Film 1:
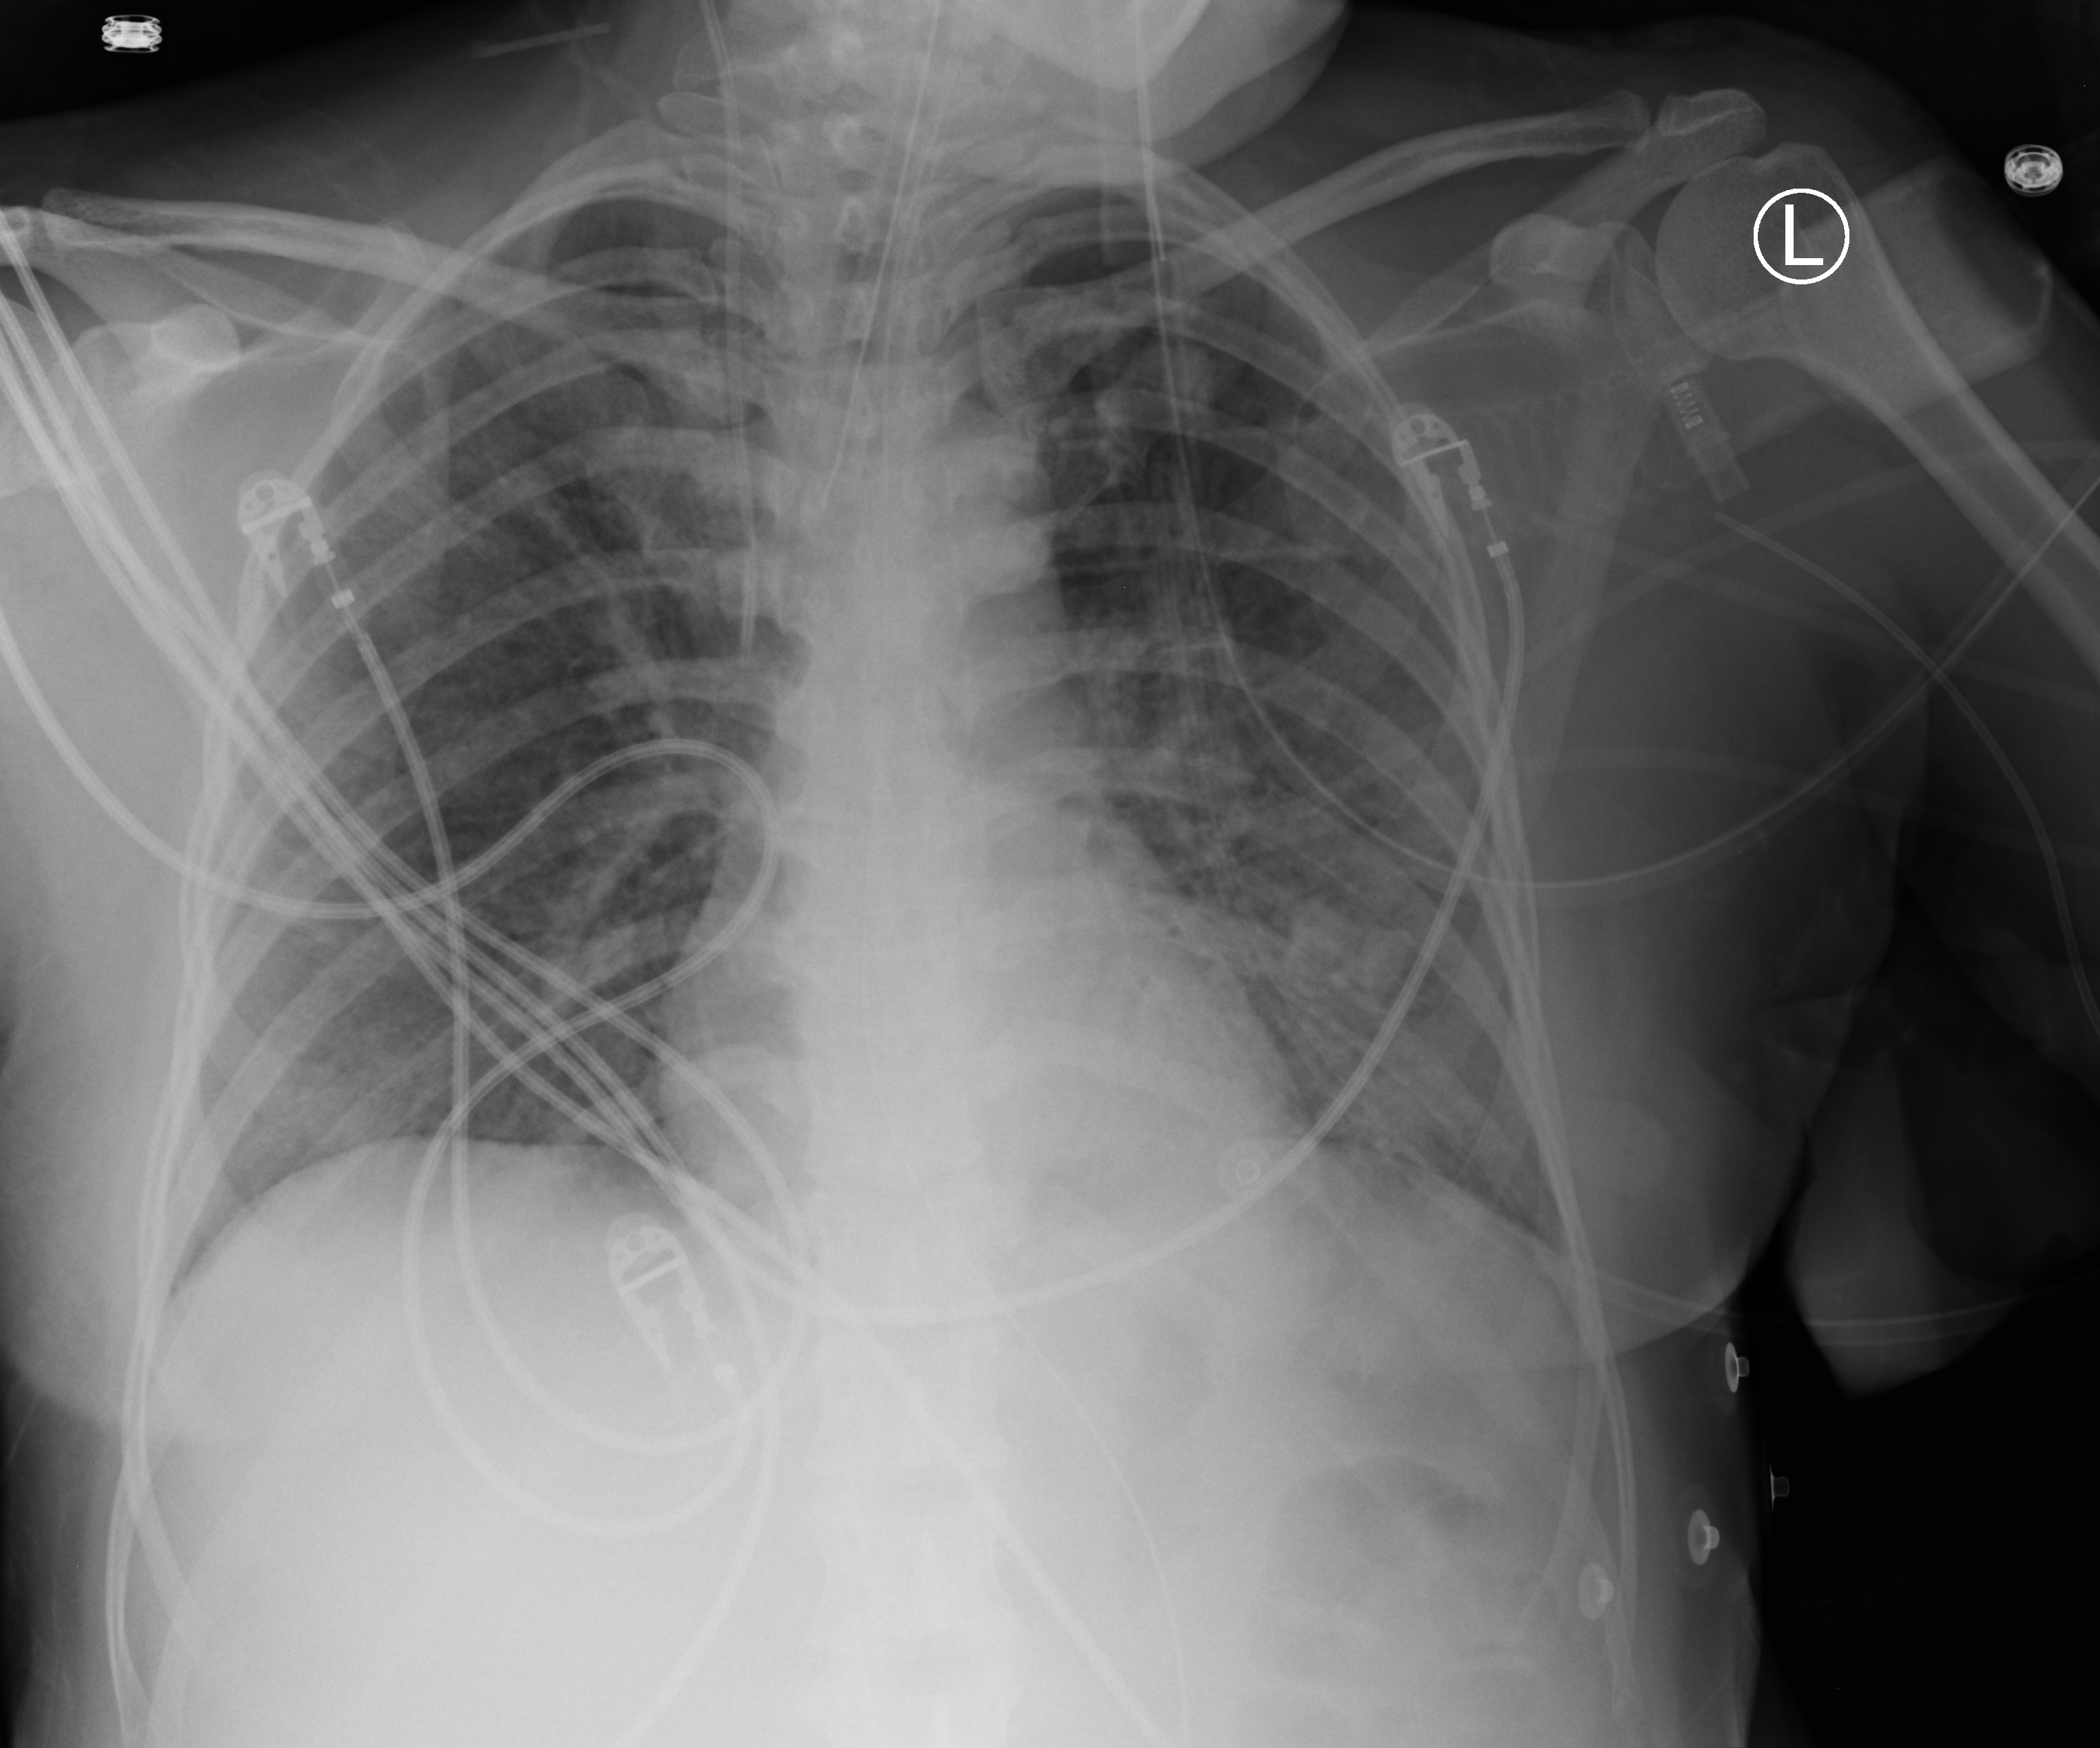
Frontal chest film.
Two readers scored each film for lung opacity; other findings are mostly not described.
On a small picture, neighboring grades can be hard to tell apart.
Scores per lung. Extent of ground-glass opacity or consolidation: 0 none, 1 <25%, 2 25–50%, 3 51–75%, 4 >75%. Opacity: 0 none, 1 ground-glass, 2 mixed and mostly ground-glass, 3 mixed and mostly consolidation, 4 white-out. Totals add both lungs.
Reader 1: extent right 3, left 2 (total 5); opacity right 1, left 1 (total 2).
Reader 2: extent right 4, left 3 (total 7); opacity right 1, left 2 (total 3).
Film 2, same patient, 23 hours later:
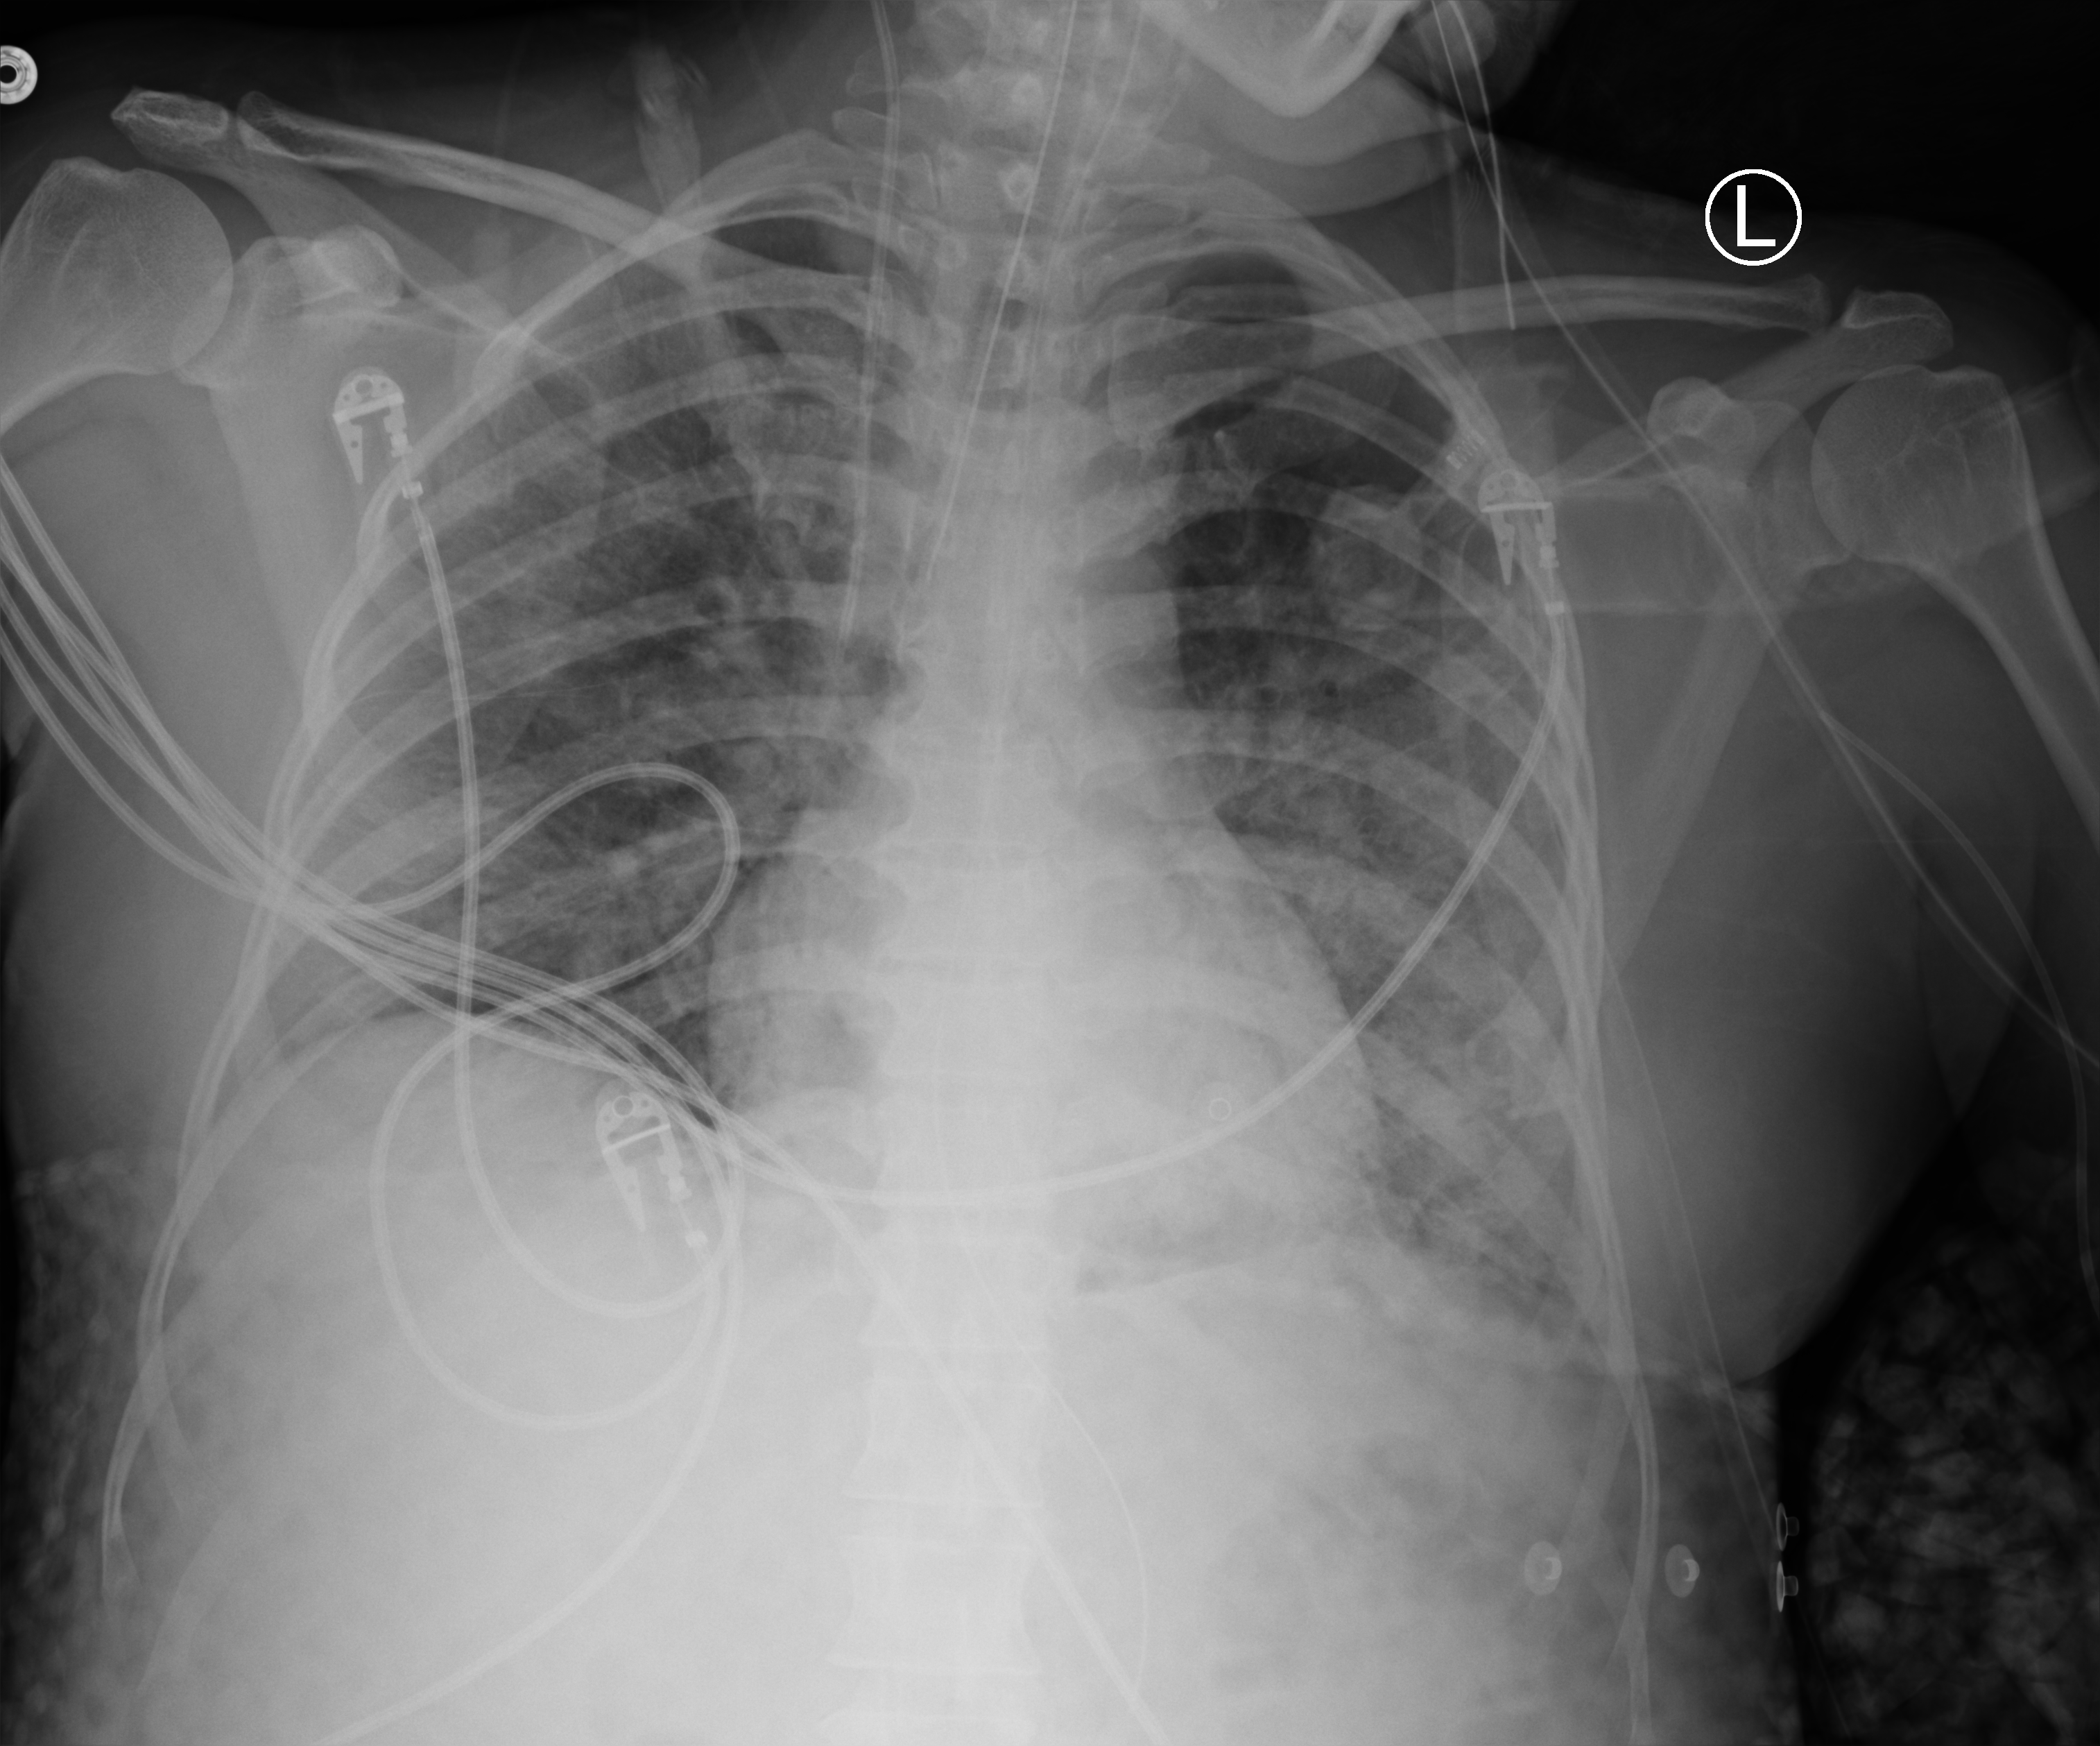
Reader 1: extent right 3, left 3 (total 6); opacity right 1, left 1 (total 2).
Reader 2: extent right 4, left 3 (total 7); opacity right 1, left 2 (total 3).
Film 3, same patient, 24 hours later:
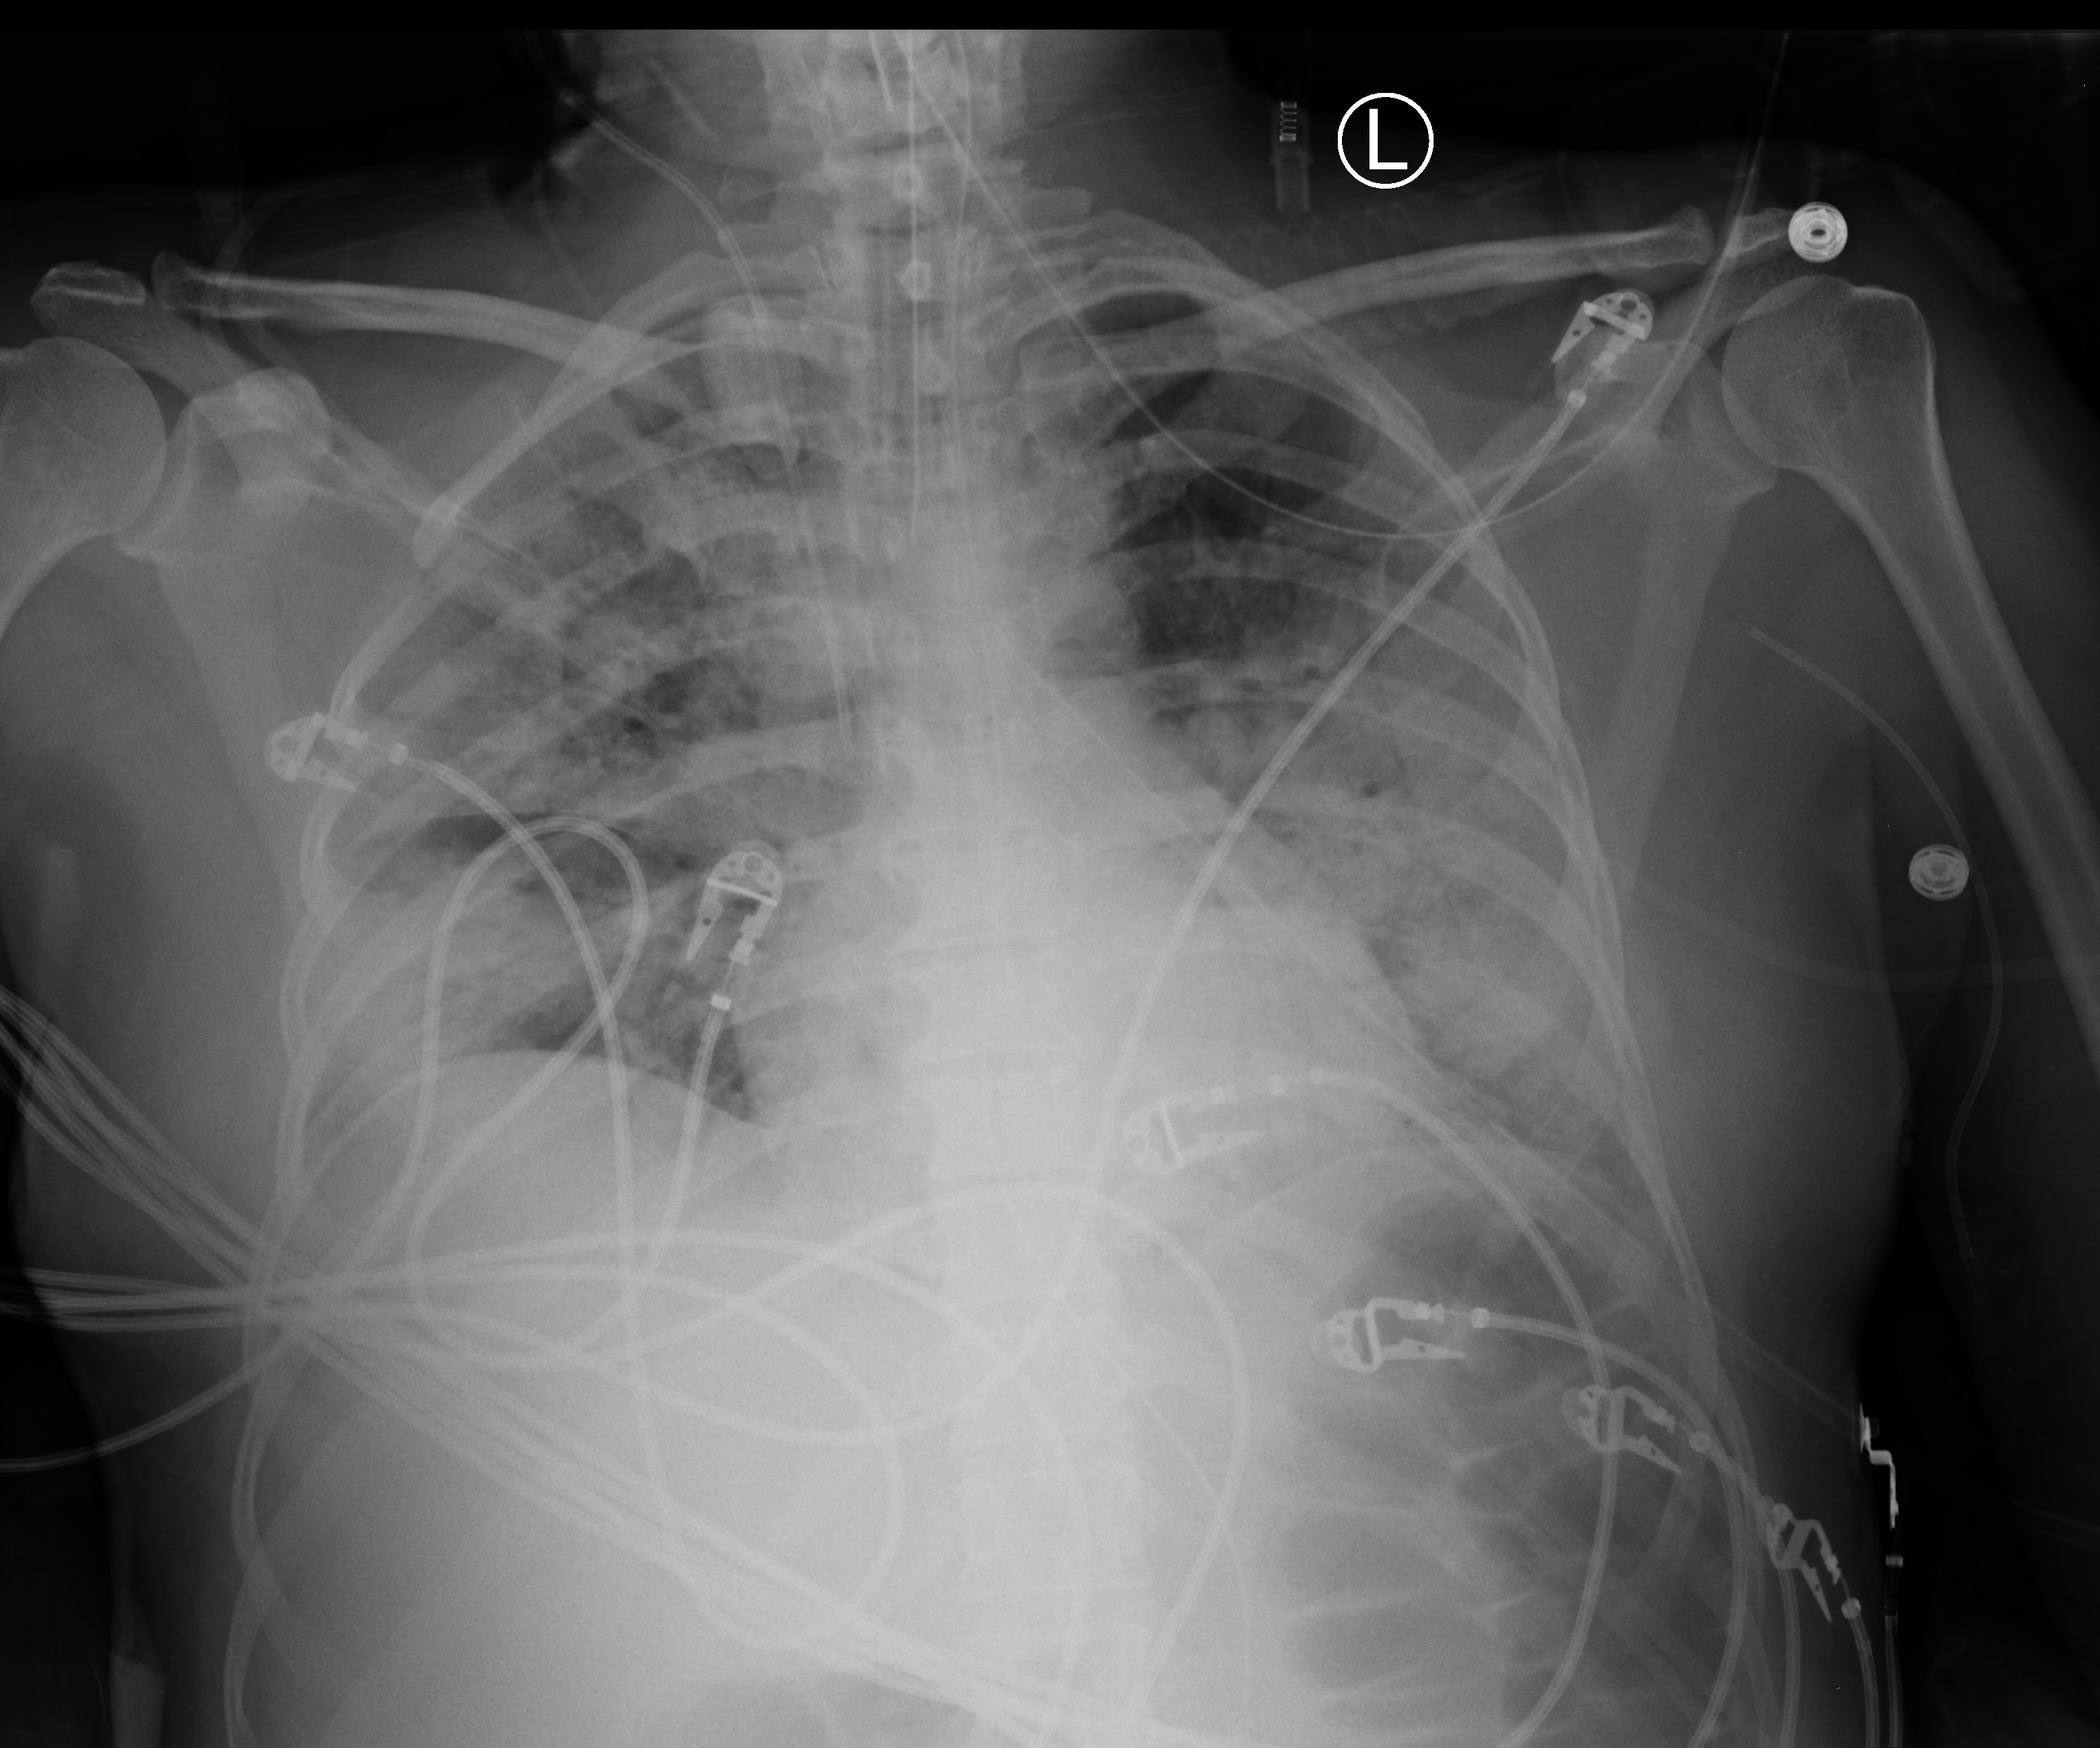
Reader 1: extent right 4, left 3 (total 7); opacity right 3, left 3 (total 6).
Reader 2: extent right 4, left 3 (total 7); opacity right 3, left 3 (total 6).
From the first film to the last, mean total extent rose from 6 to 7 of 8.